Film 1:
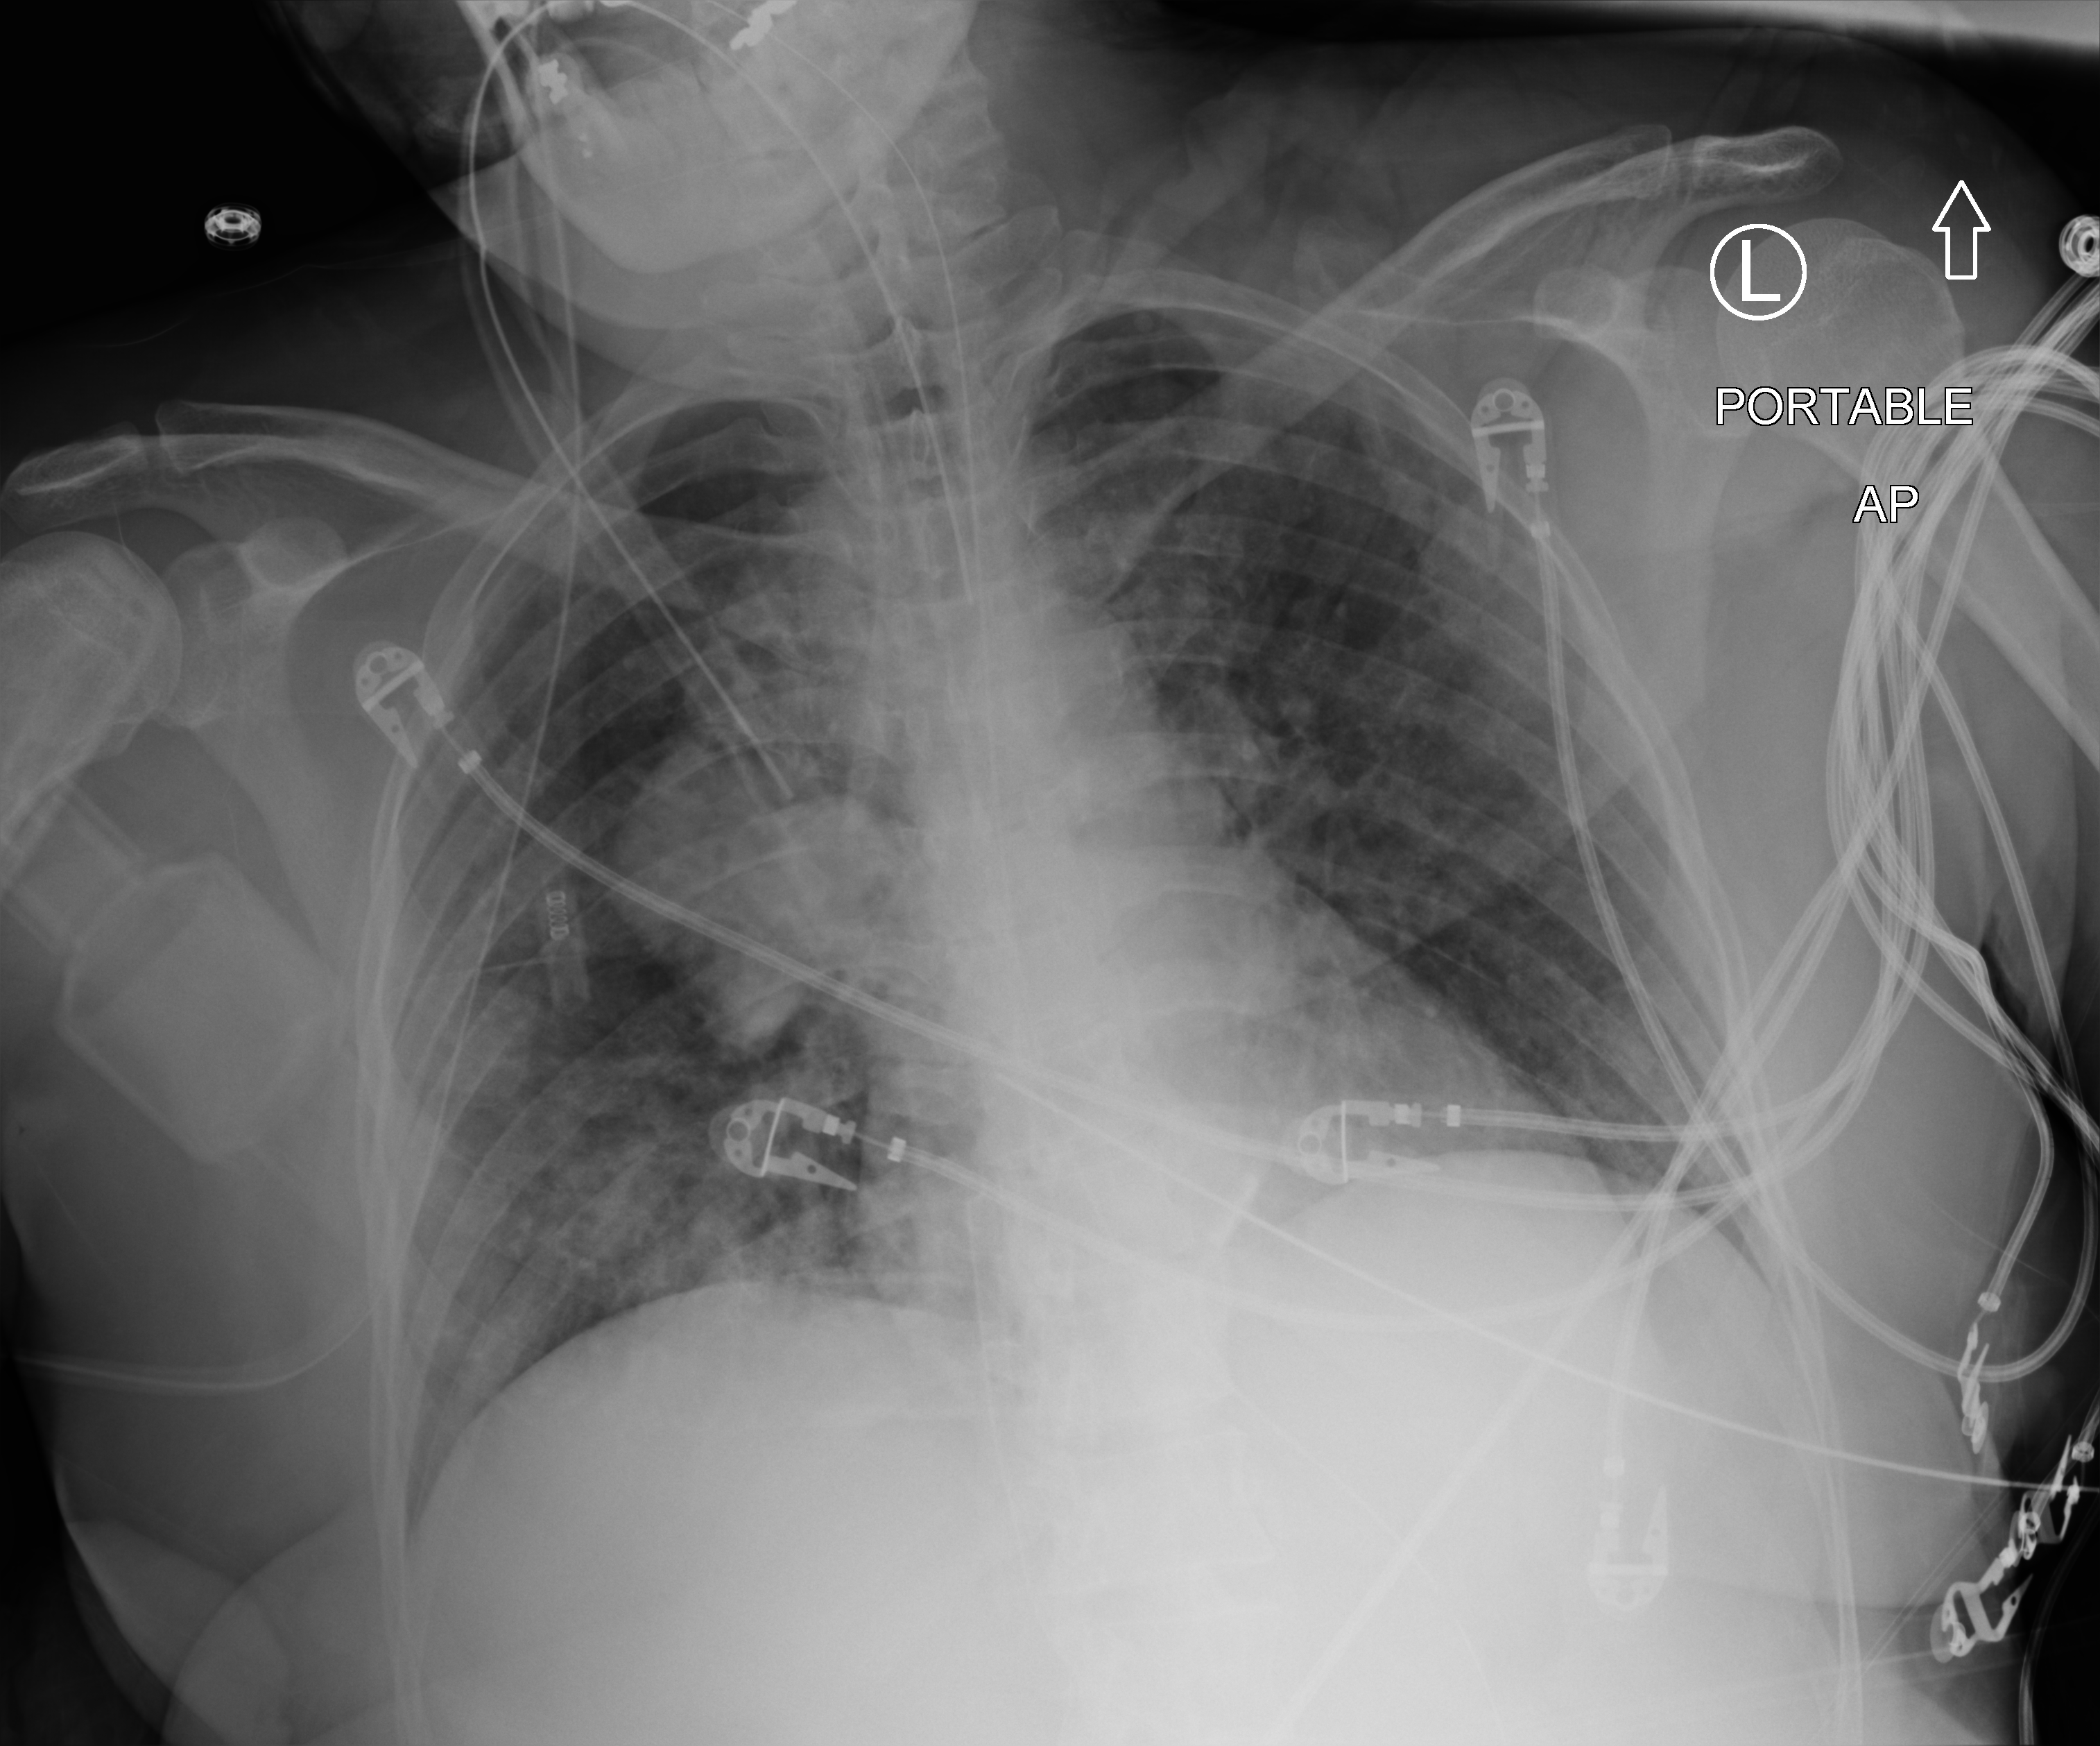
Chest X-ray, frontal view.
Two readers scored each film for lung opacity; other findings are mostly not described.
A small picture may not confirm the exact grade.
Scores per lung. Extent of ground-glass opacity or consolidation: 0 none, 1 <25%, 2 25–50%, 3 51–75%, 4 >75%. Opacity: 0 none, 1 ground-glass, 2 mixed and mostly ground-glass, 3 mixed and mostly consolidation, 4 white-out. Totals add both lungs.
Reader 1: extent right 3, left 3 (total 6); opacity right 2, left 2 (total 4).
Reader 2: extent right 2, left 2 (total 4); opacity right 2, left 2 (total 4).
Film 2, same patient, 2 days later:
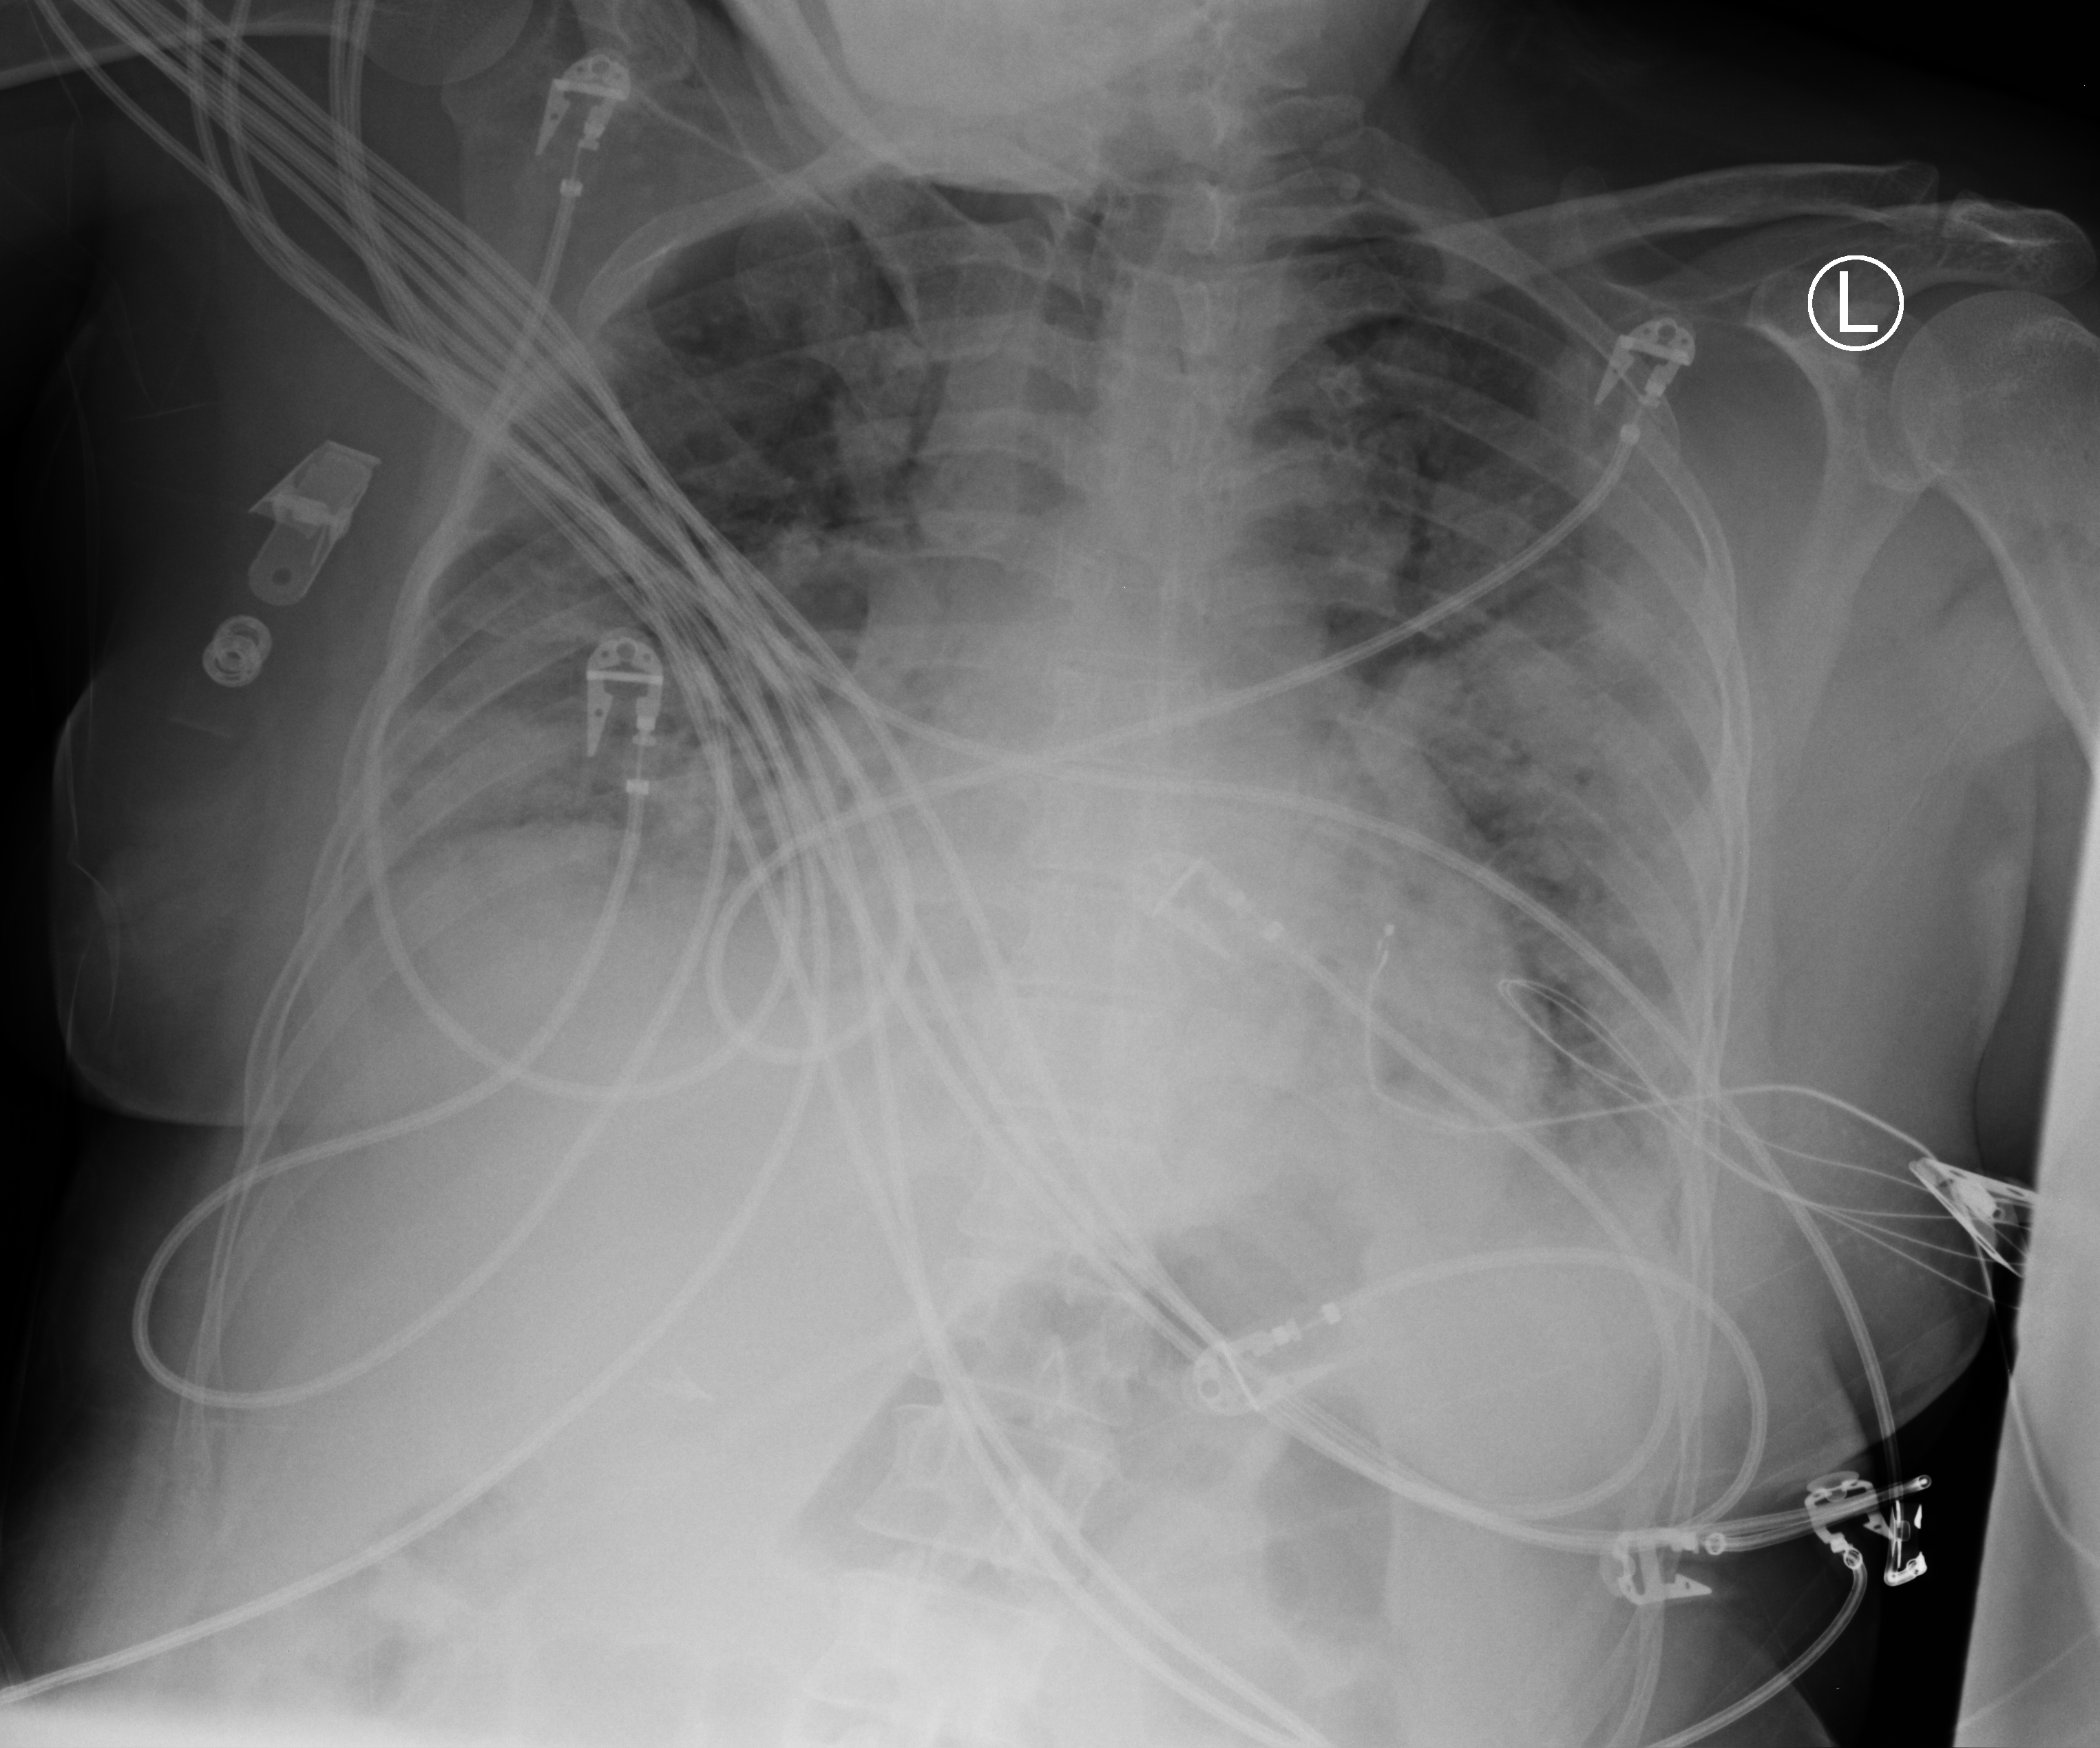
Reader 1: extent right 4, left 4 (total 8); opacity right 2, left 3 (total 5).
Reader 2: extent right 3, left 3 (total 6); opacity right 3, left 3 (total 6).
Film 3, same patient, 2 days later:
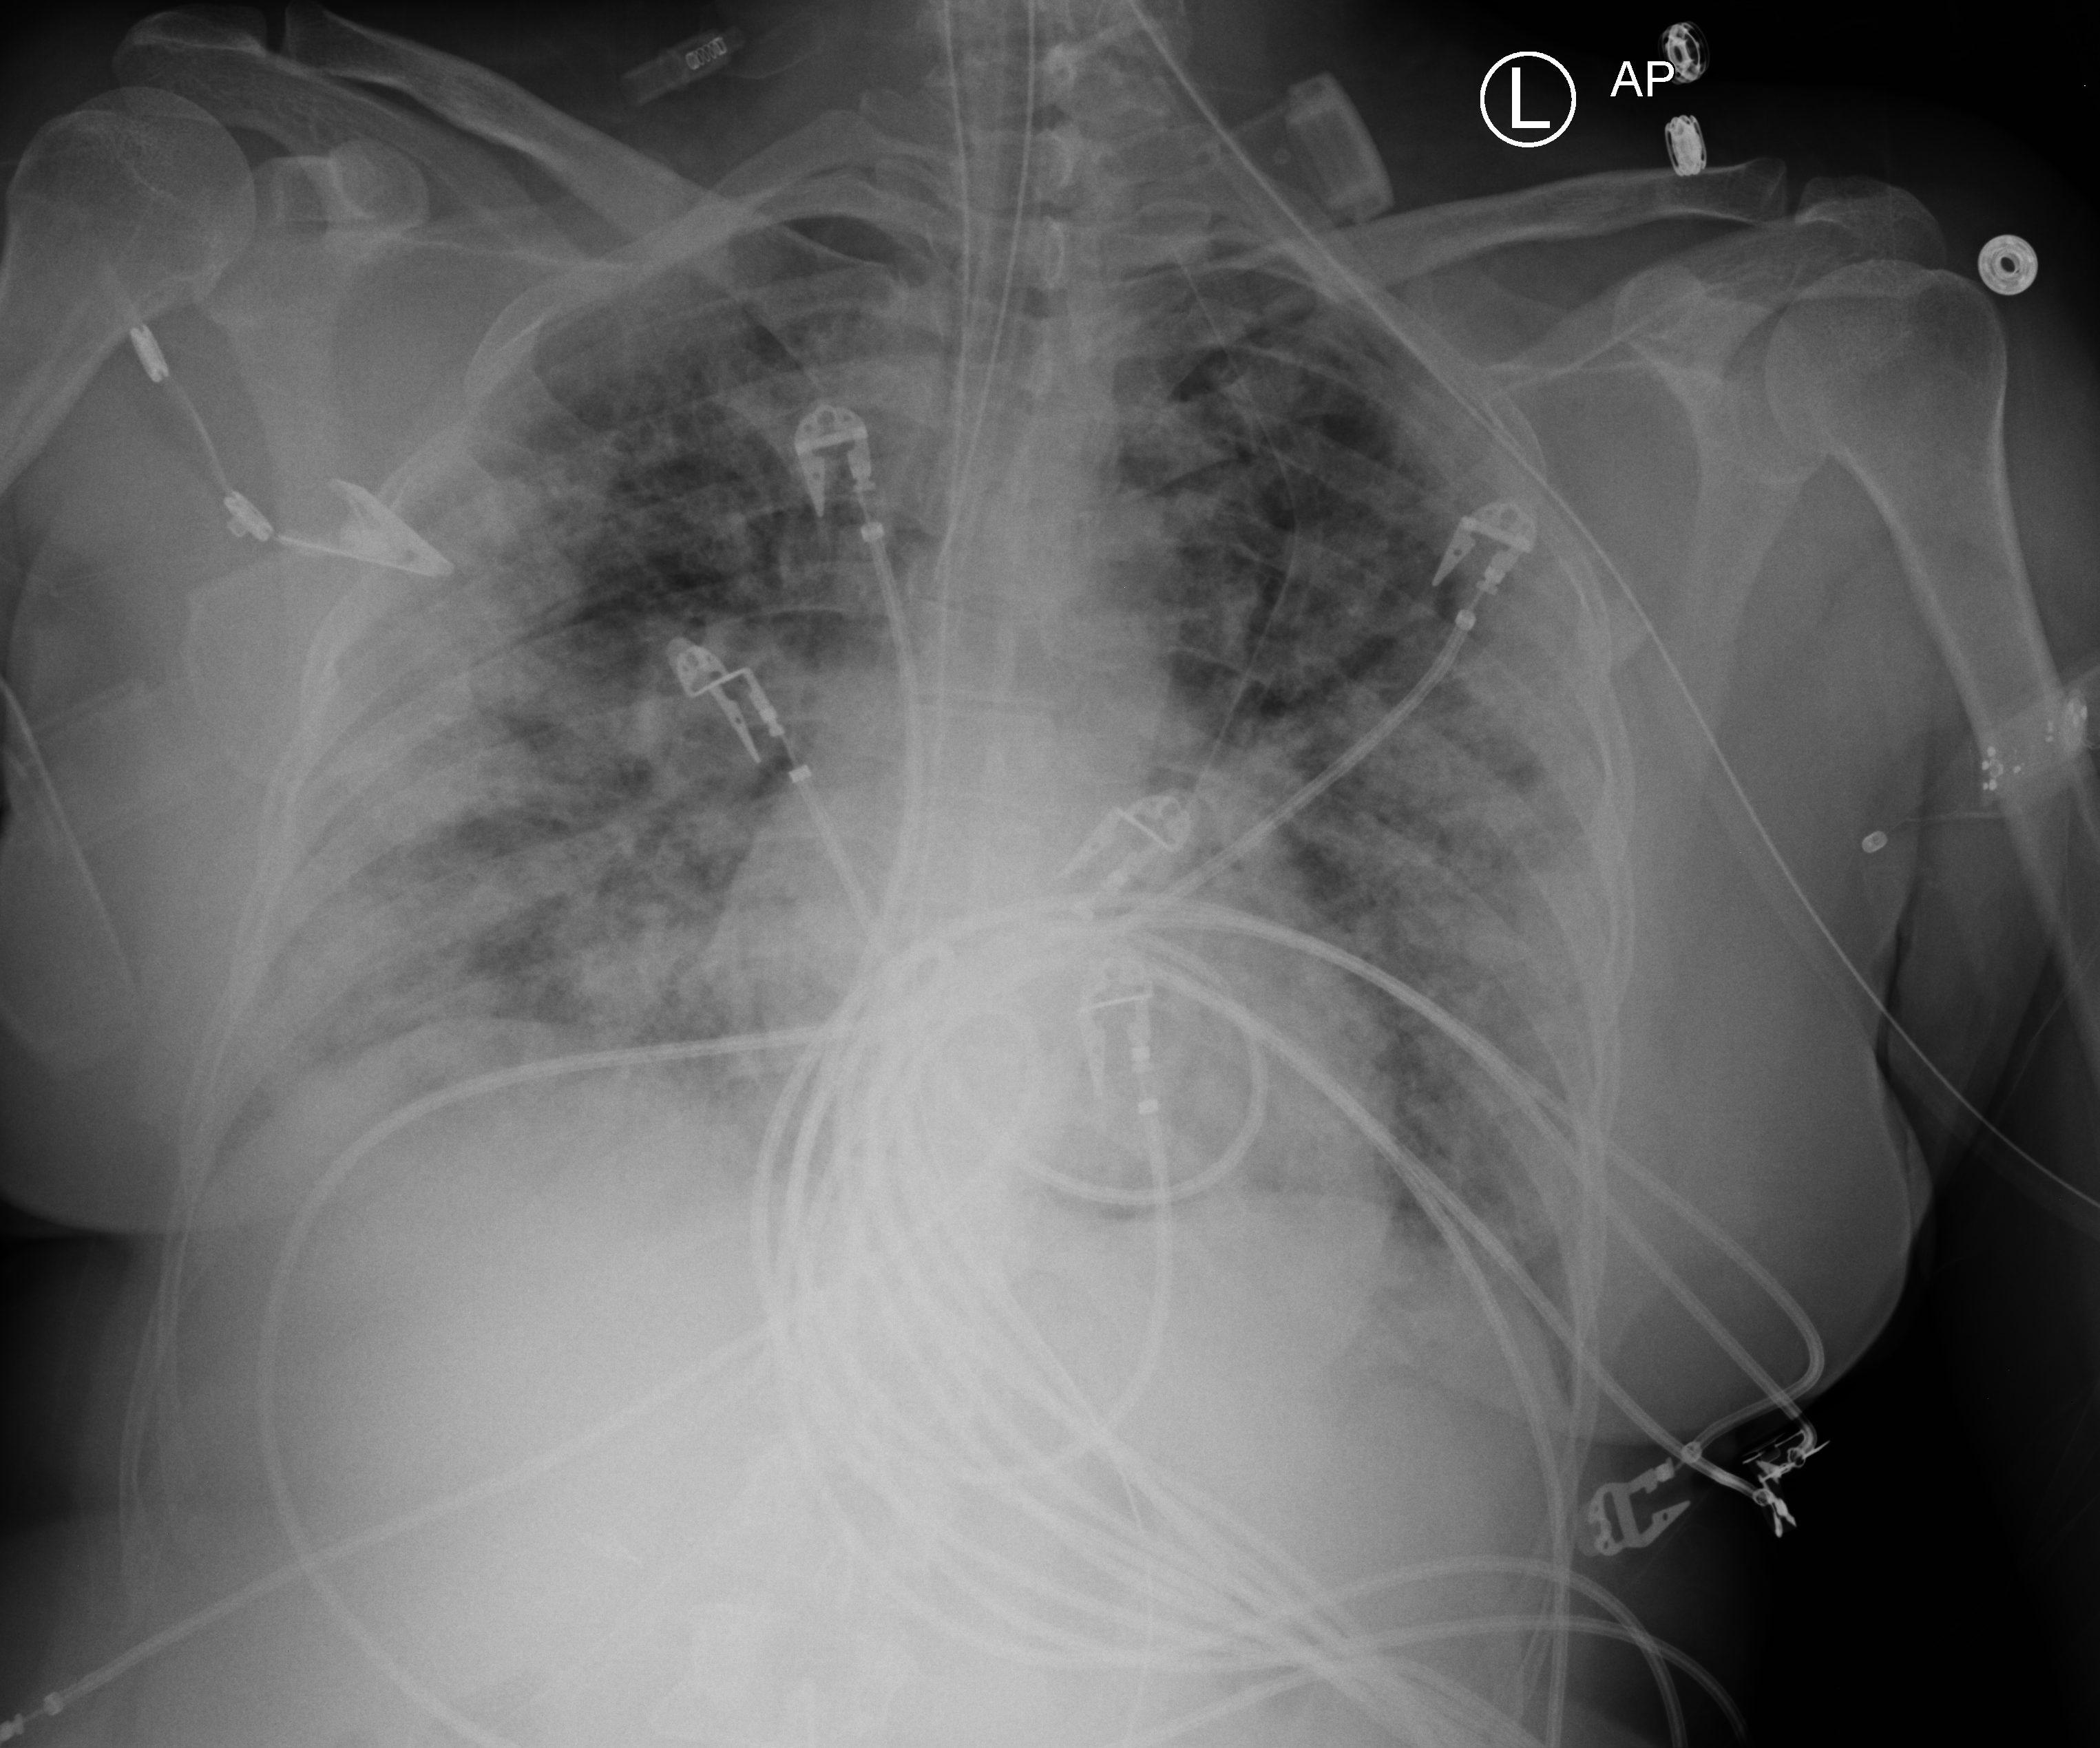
Reader 1: extent right 4, left 4 (total 8); opacity right 3, left 3 (total 6).
Reader 2: extent right 4, left 4 (total 8); opacity right 3, left 3 (total 6).
Mean total extent rose from 5 of 8 on the first film to 8 on the last.